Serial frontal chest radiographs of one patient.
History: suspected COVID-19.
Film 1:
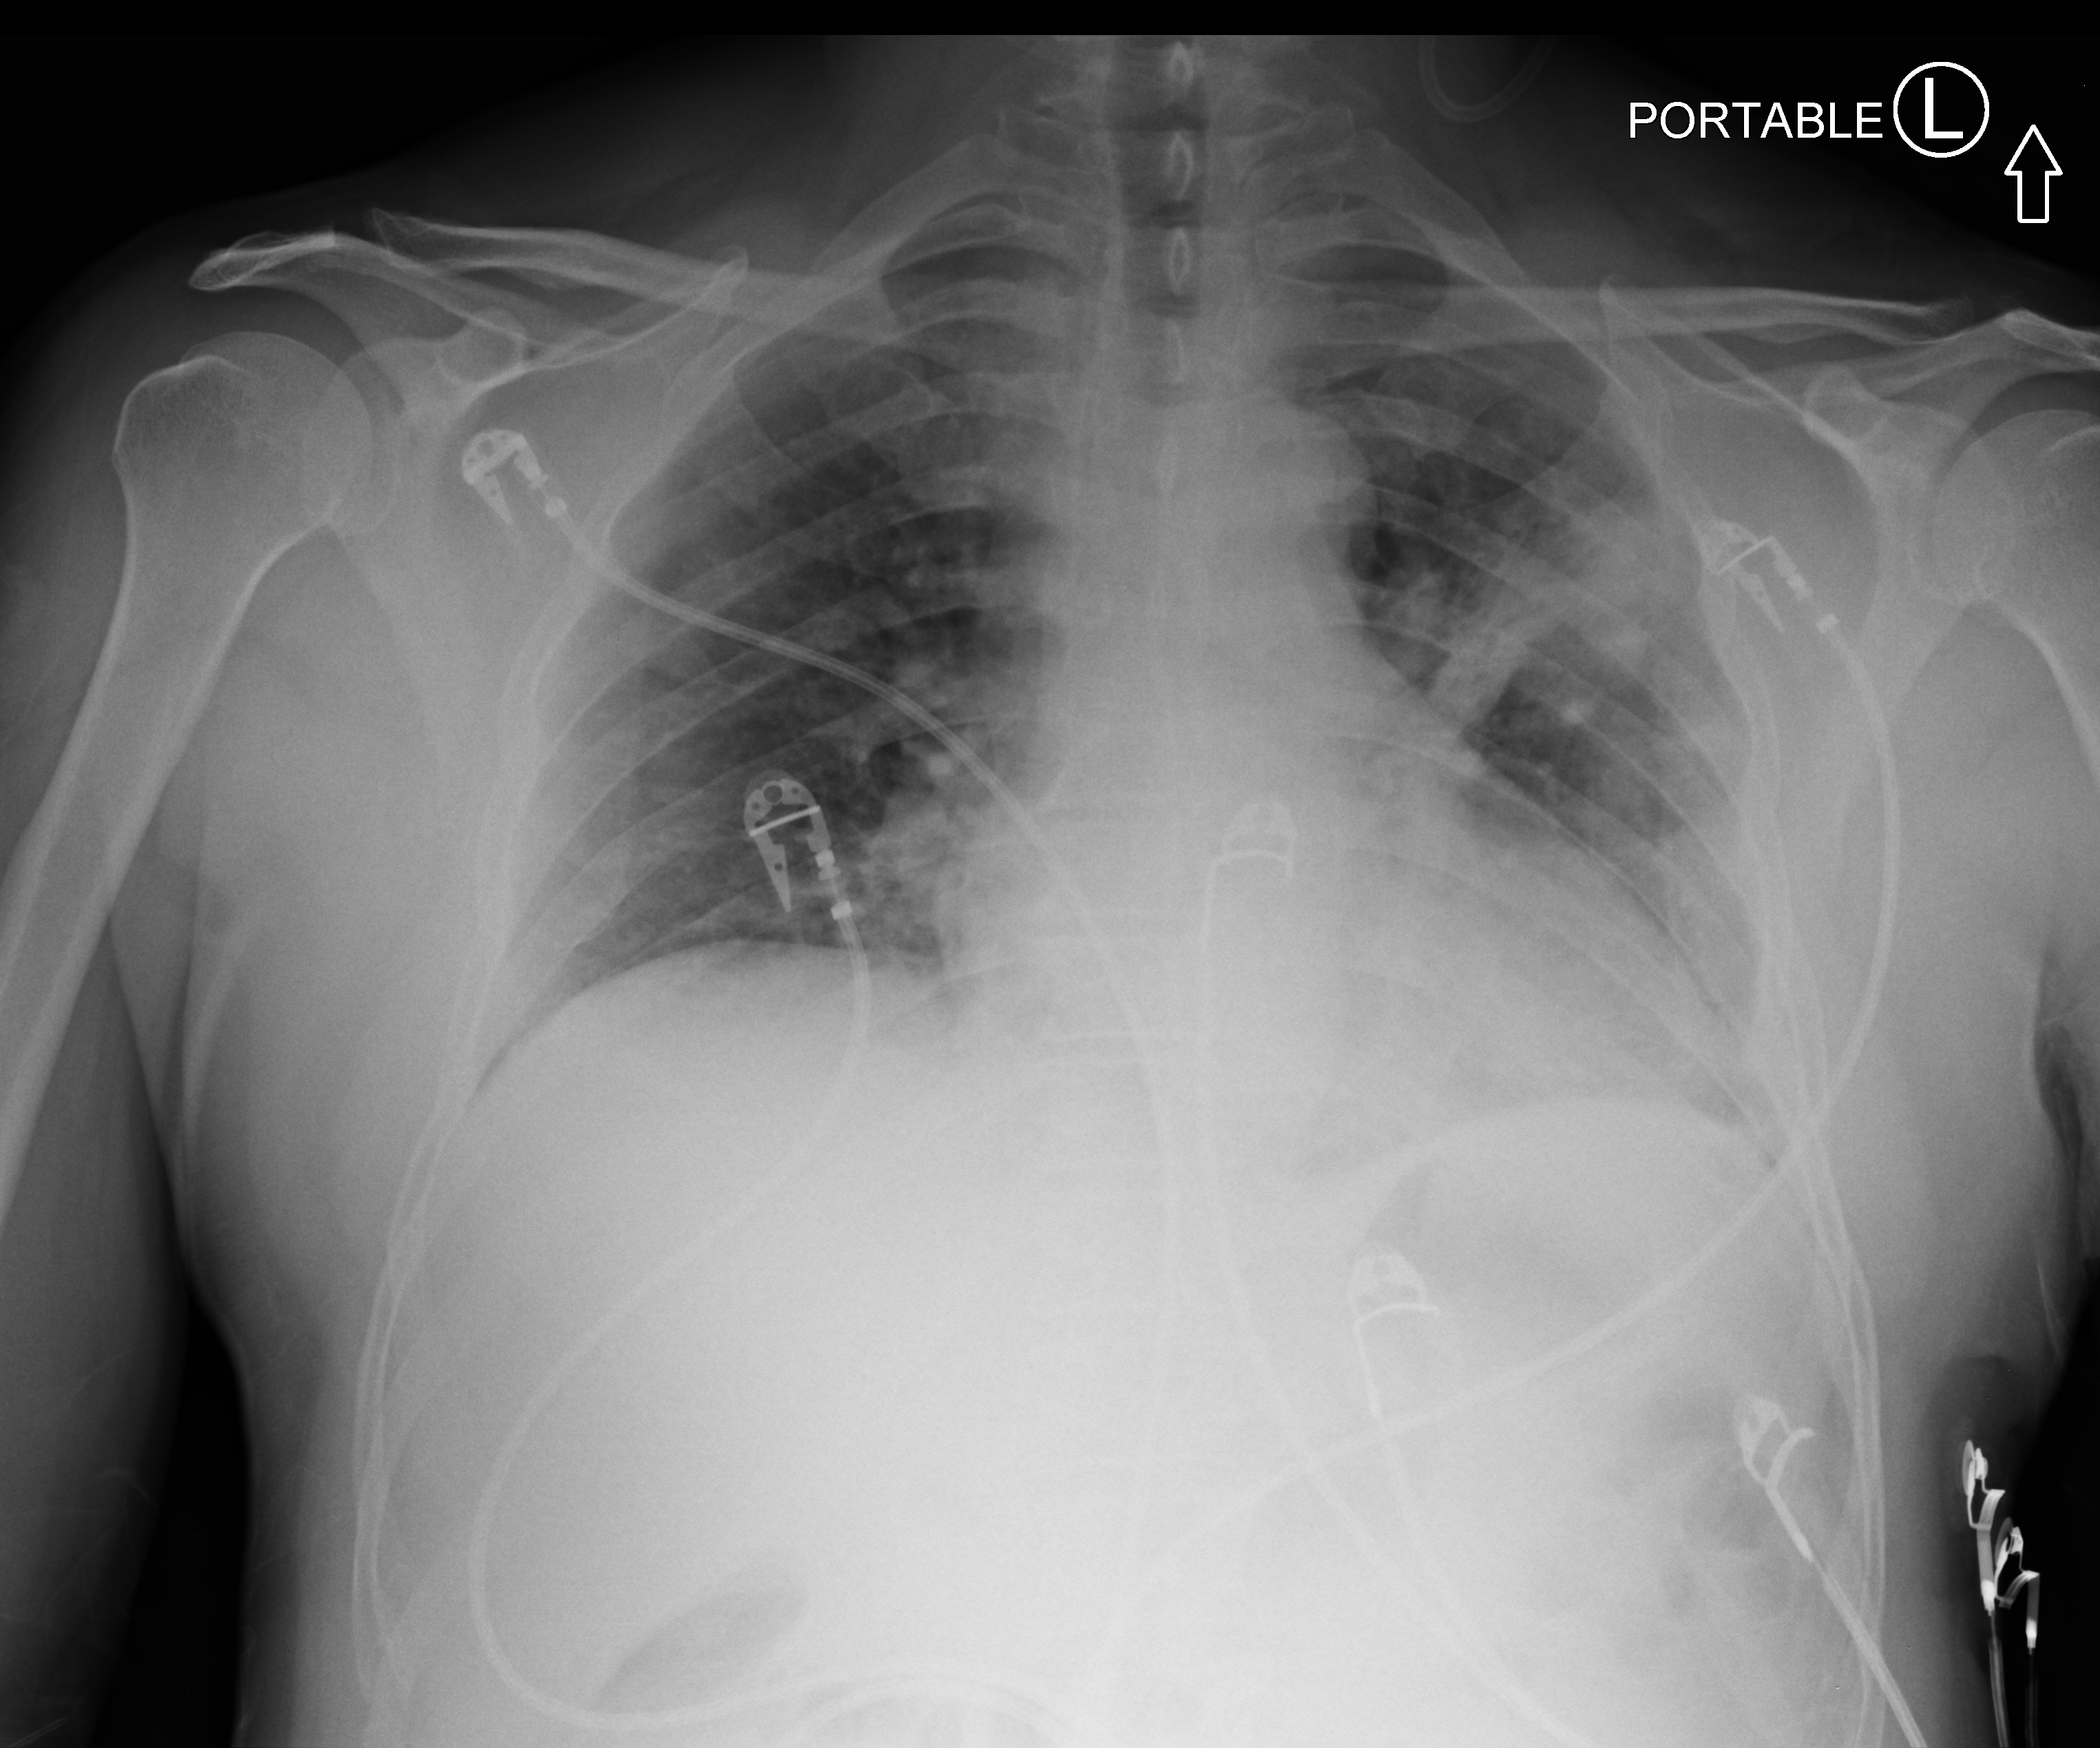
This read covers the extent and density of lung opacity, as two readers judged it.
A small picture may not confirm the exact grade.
Right lung: clear to one reader; ground-glass opacity involving under 25% to the other. Left lung: mixed opacity, mostly ground-glass, involving 51–75%.
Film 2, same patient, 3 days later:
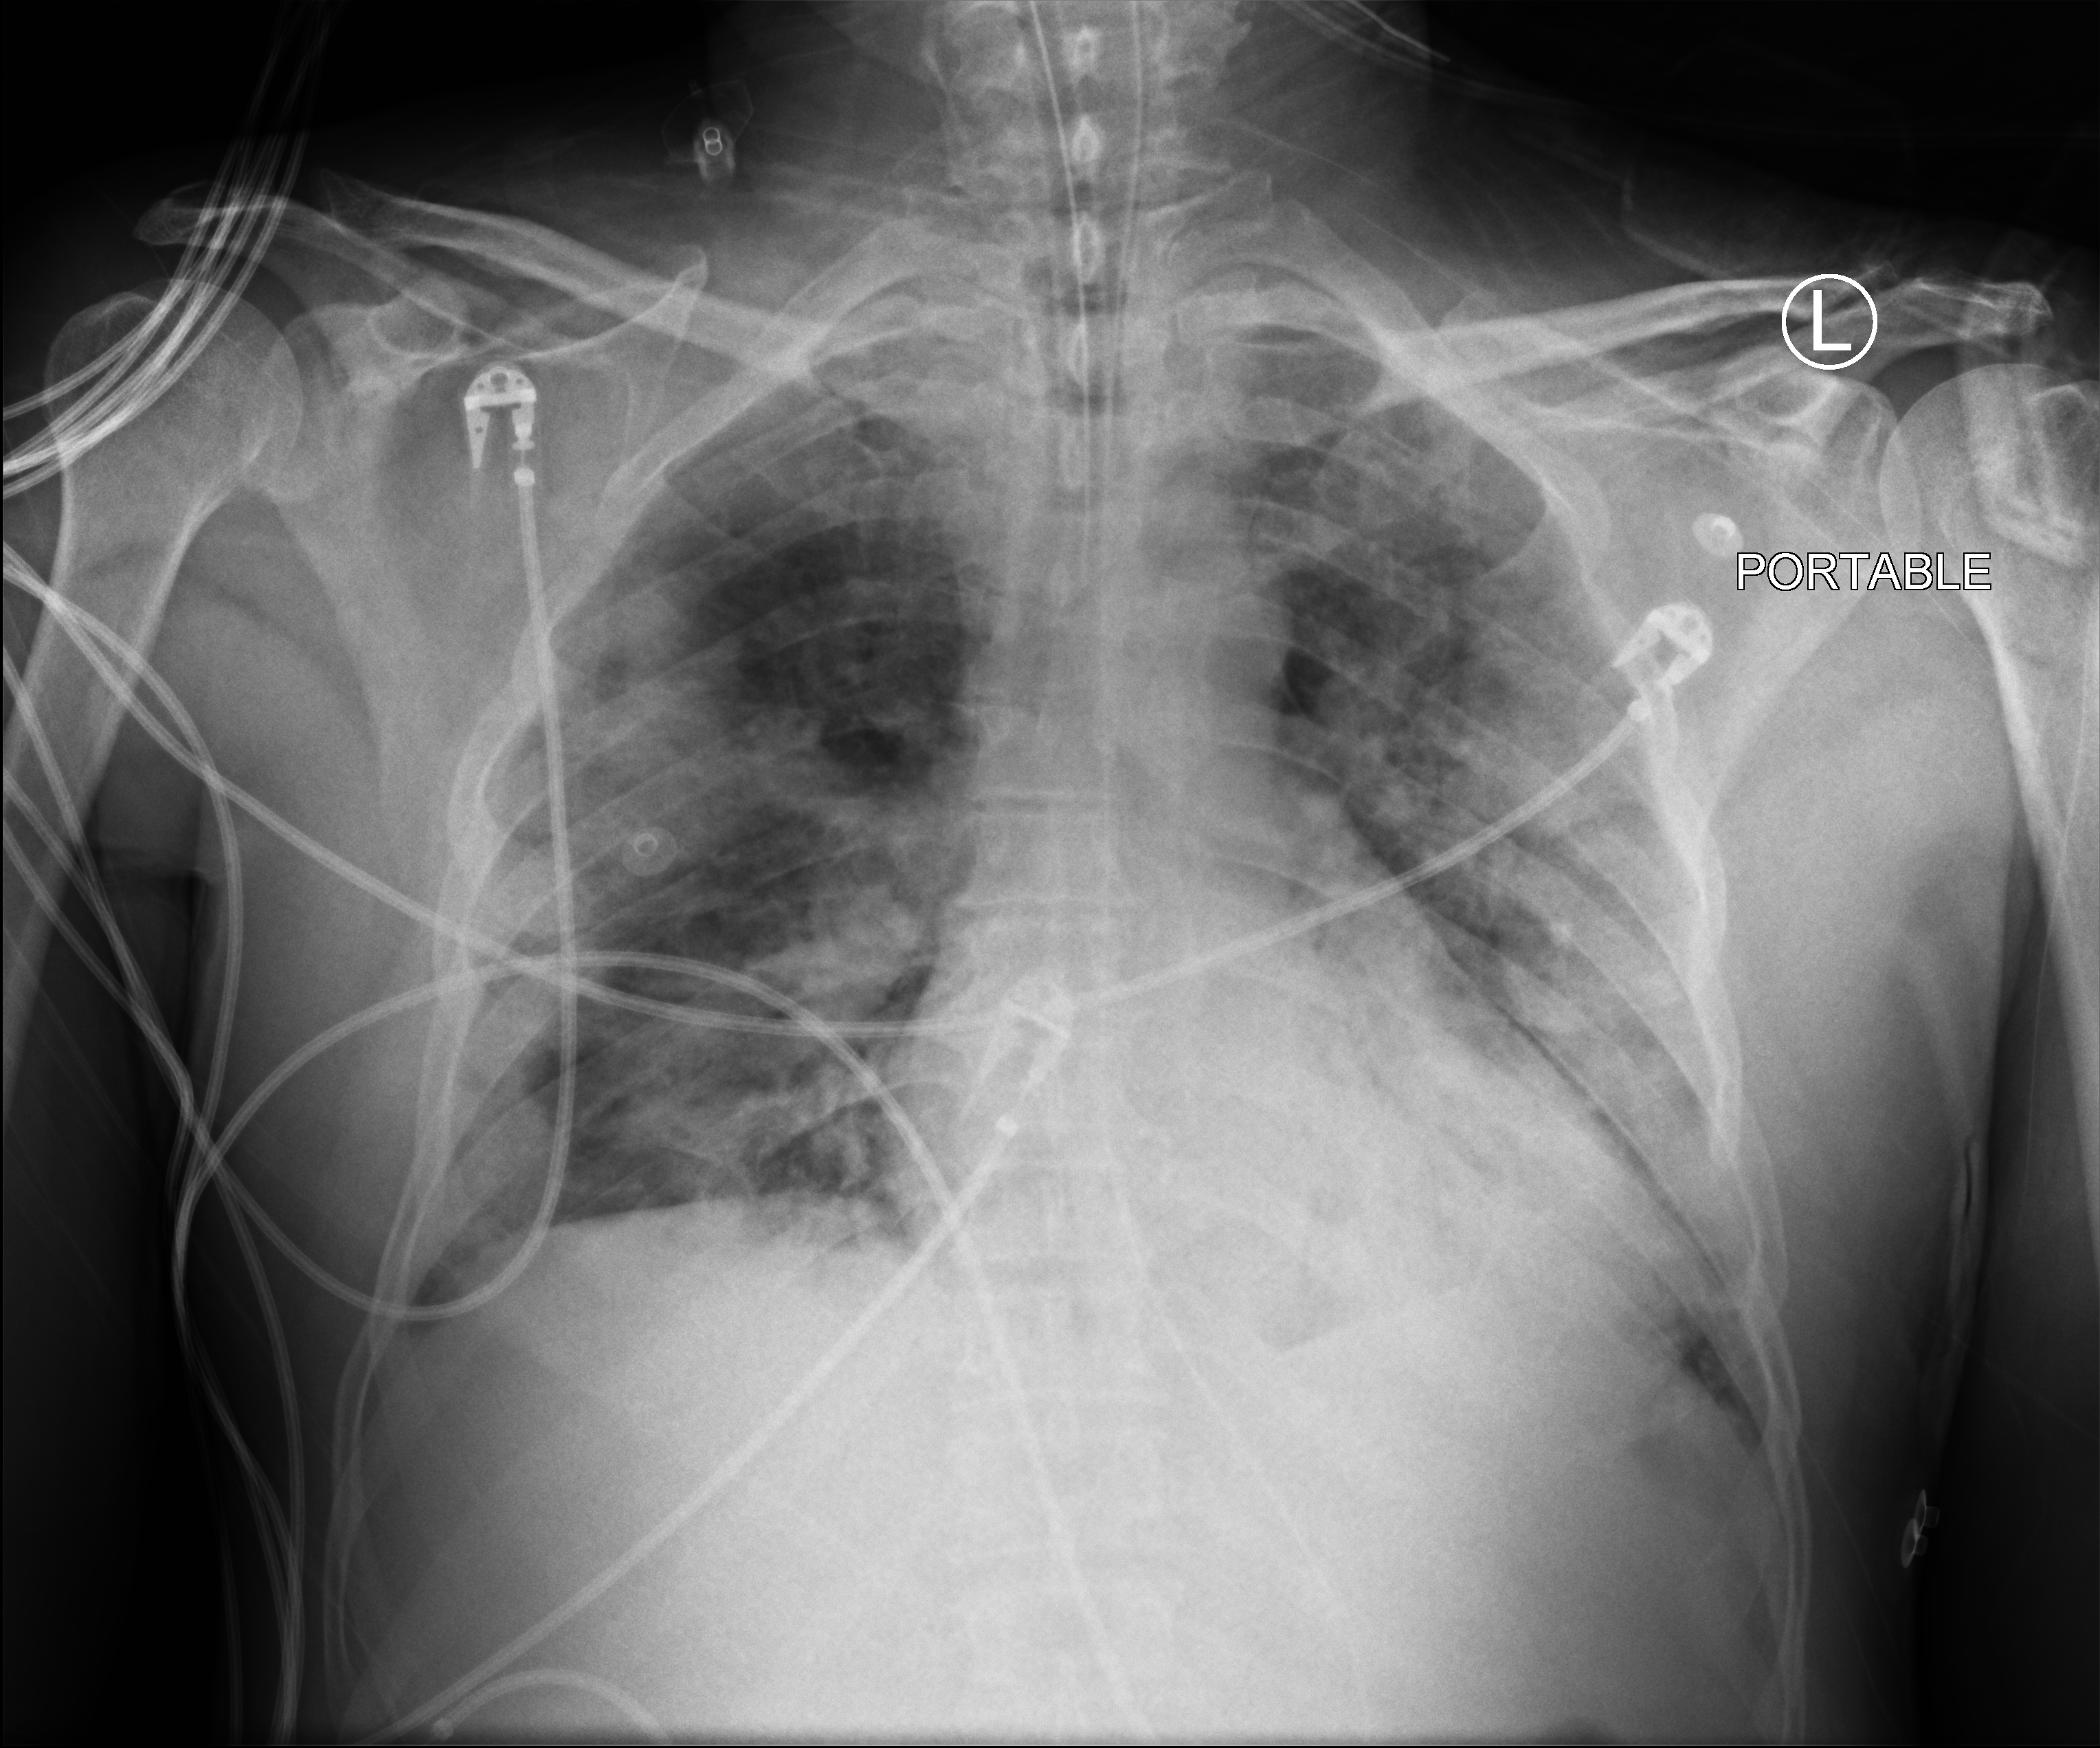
Right lung: mixed opacity, mostly ground-glass, involving 51–75%. Left lung: mixed opacity, mostly consolidation, involving 51–100% (readers differ).
Mean total extent rose from 3.5 of 8 on the first film to 6.5 on the last.